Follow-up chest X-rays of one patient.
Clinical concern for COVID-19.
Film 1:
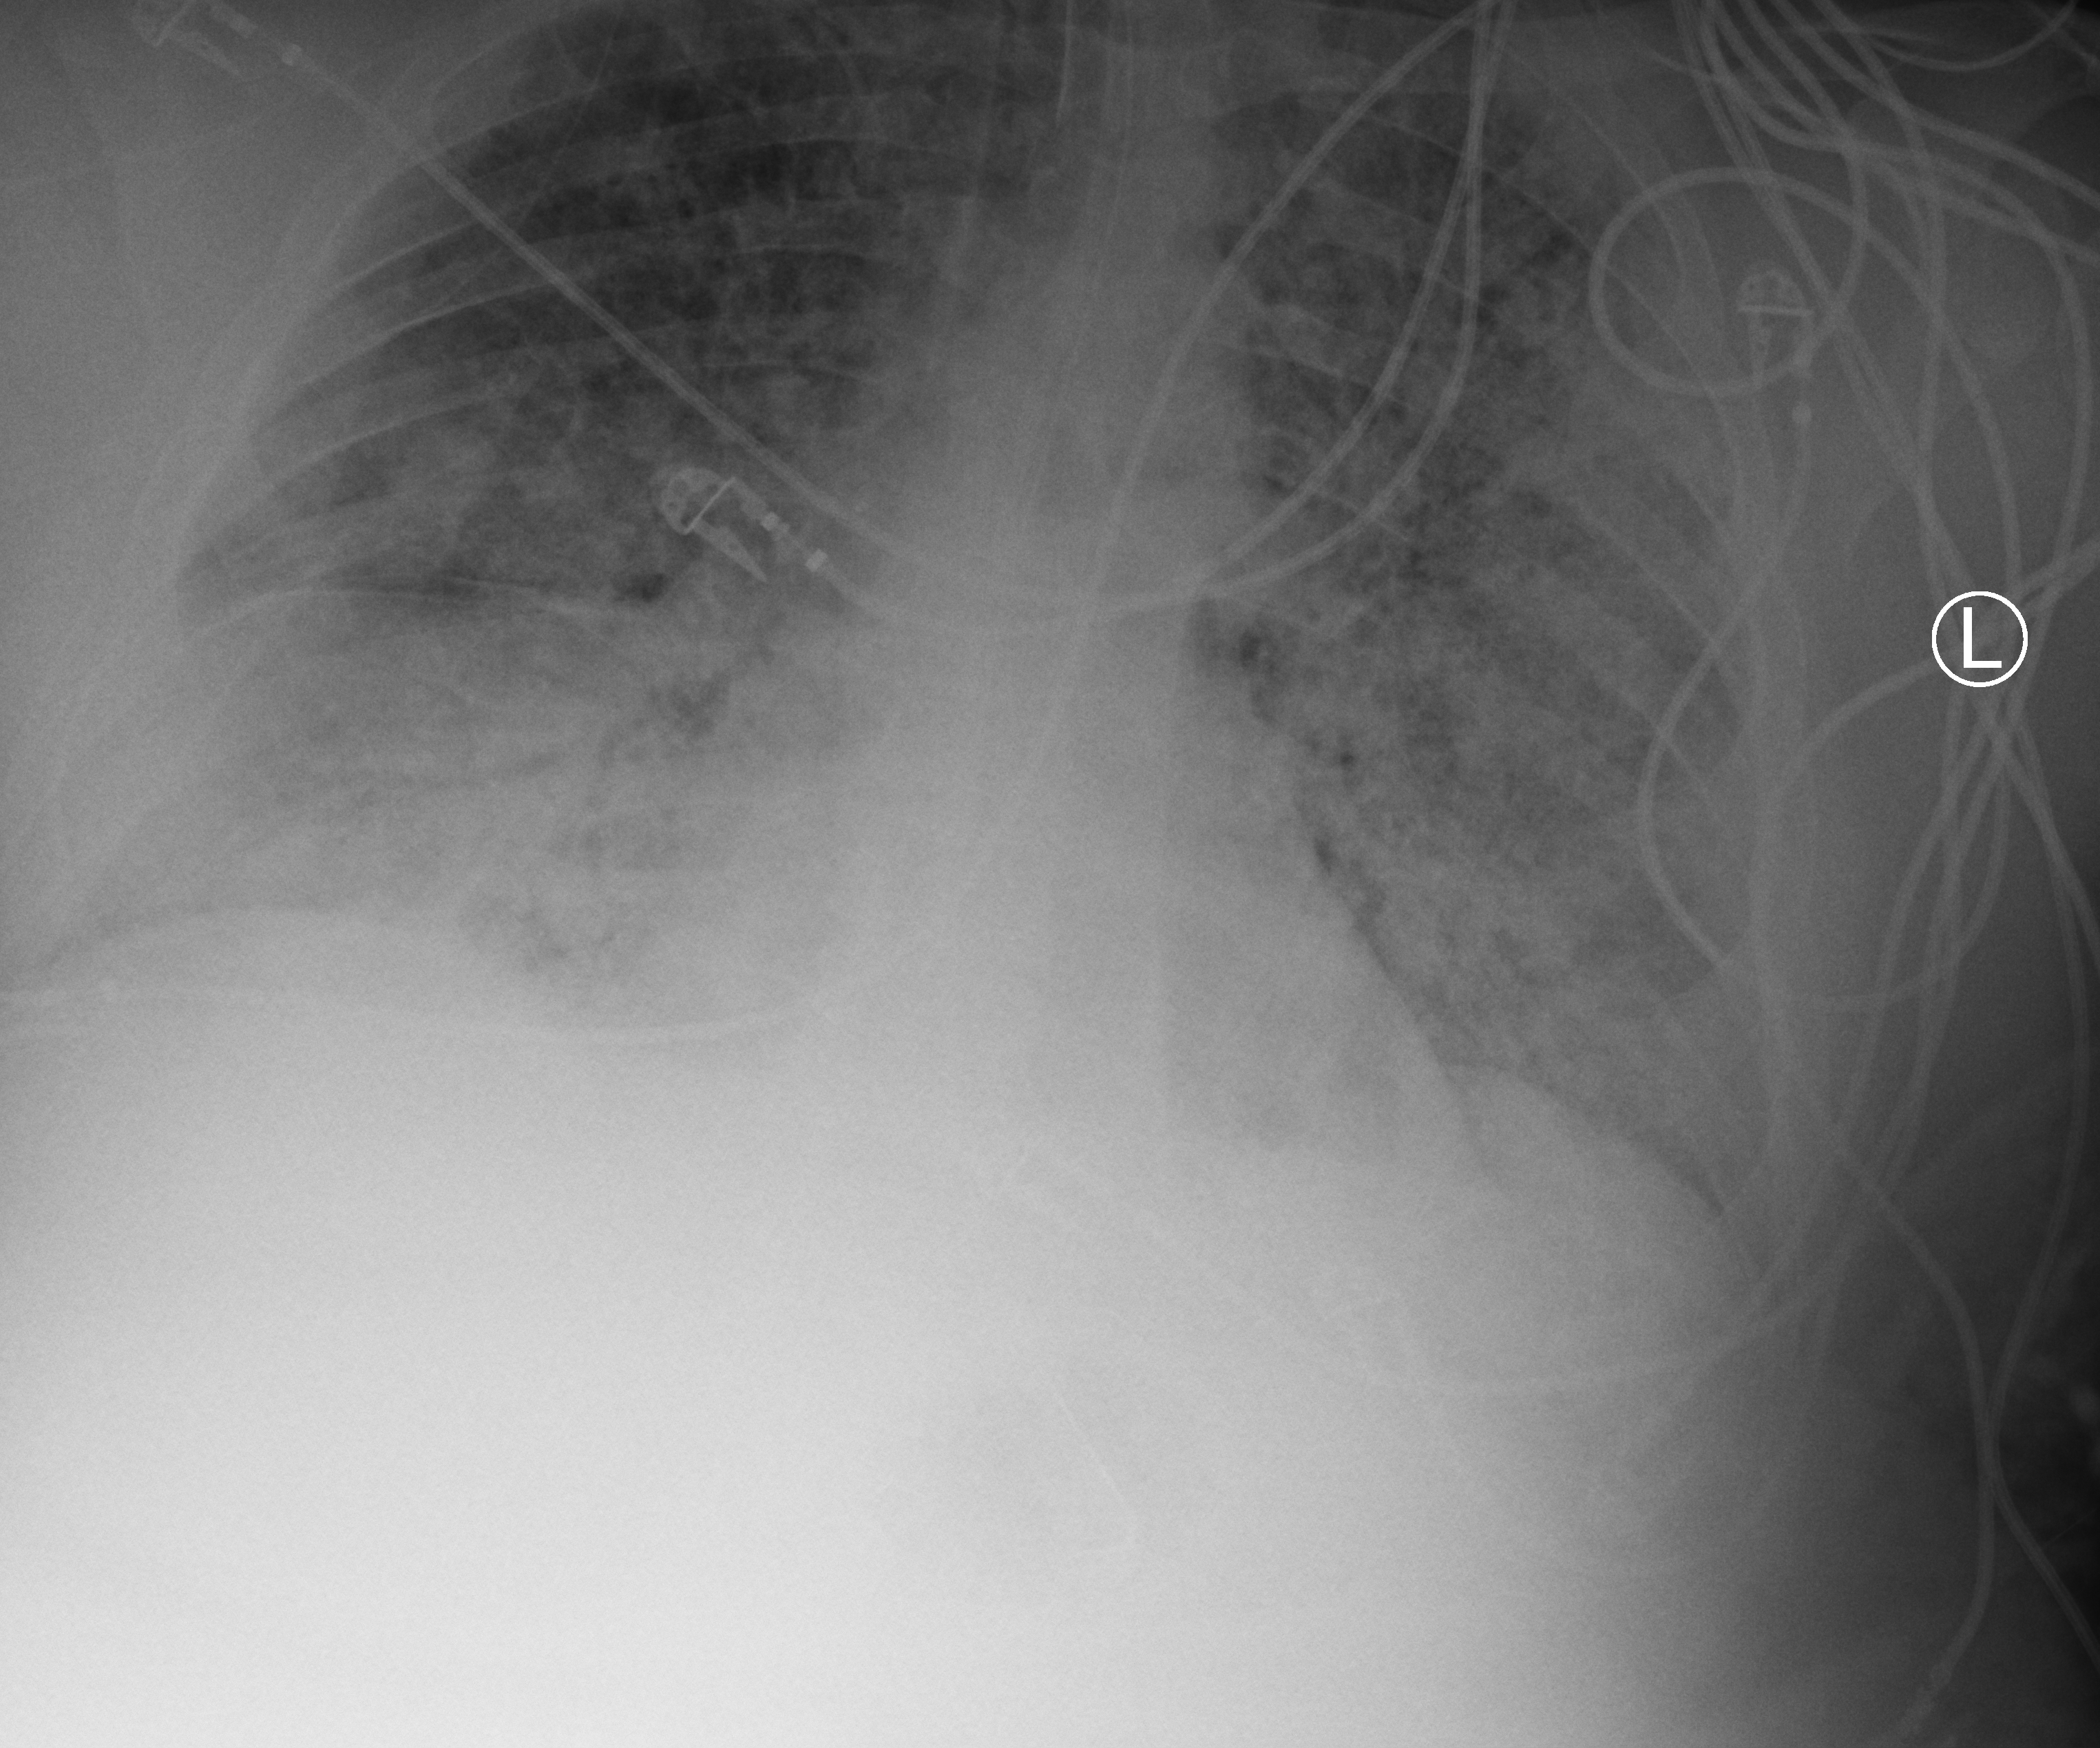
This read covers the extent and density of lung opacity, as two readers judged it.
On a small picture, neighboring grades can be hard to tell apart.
Right lung: one reader saw mixed opacity, mostly consolidation, involving 51–75%; the other saw mixed opacity, mostly ground-glass, involving over 75%. Left lung: mixed opacity, mostly consolidation, involving 51–100% (readers differ).
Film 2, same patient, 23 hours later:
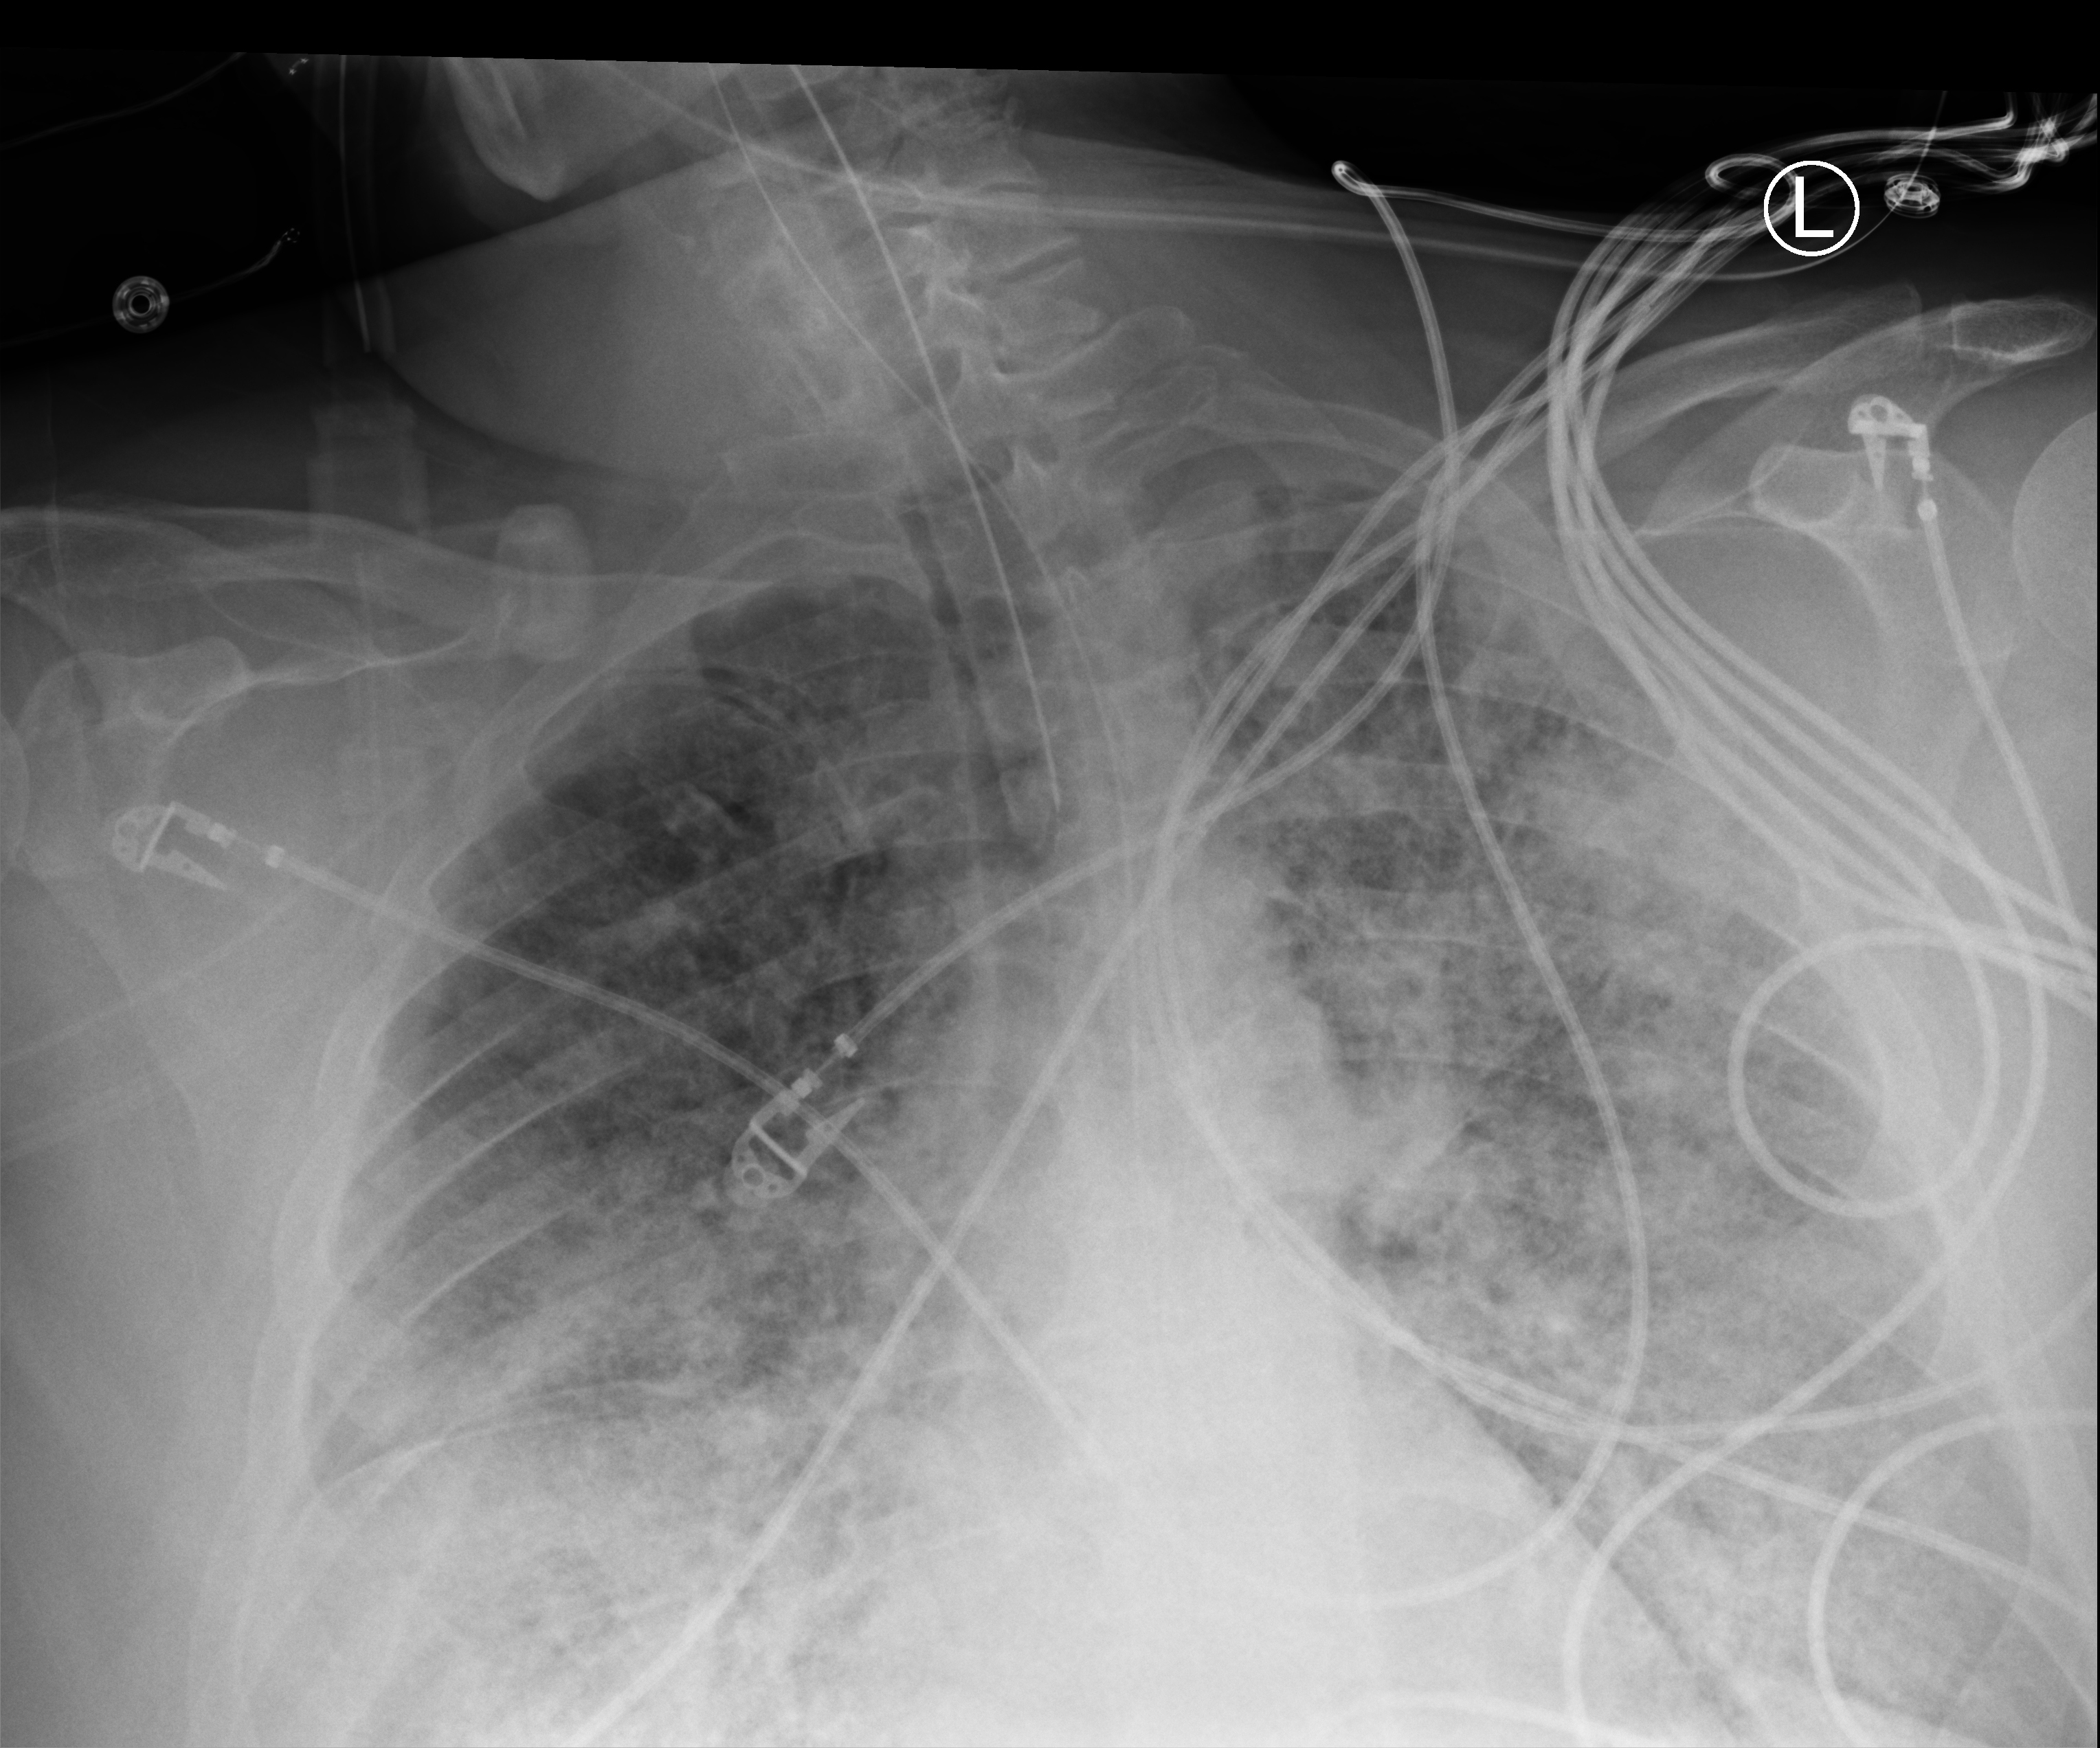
Right lung: mixed opacity, mostly consolidation, involving 51–100% (readers differ). Left lung: mixed opacity, mostly consolidation, involving over 75%.
From the first film to the last, mean total extent rose from 7 to 7.5 of 8.